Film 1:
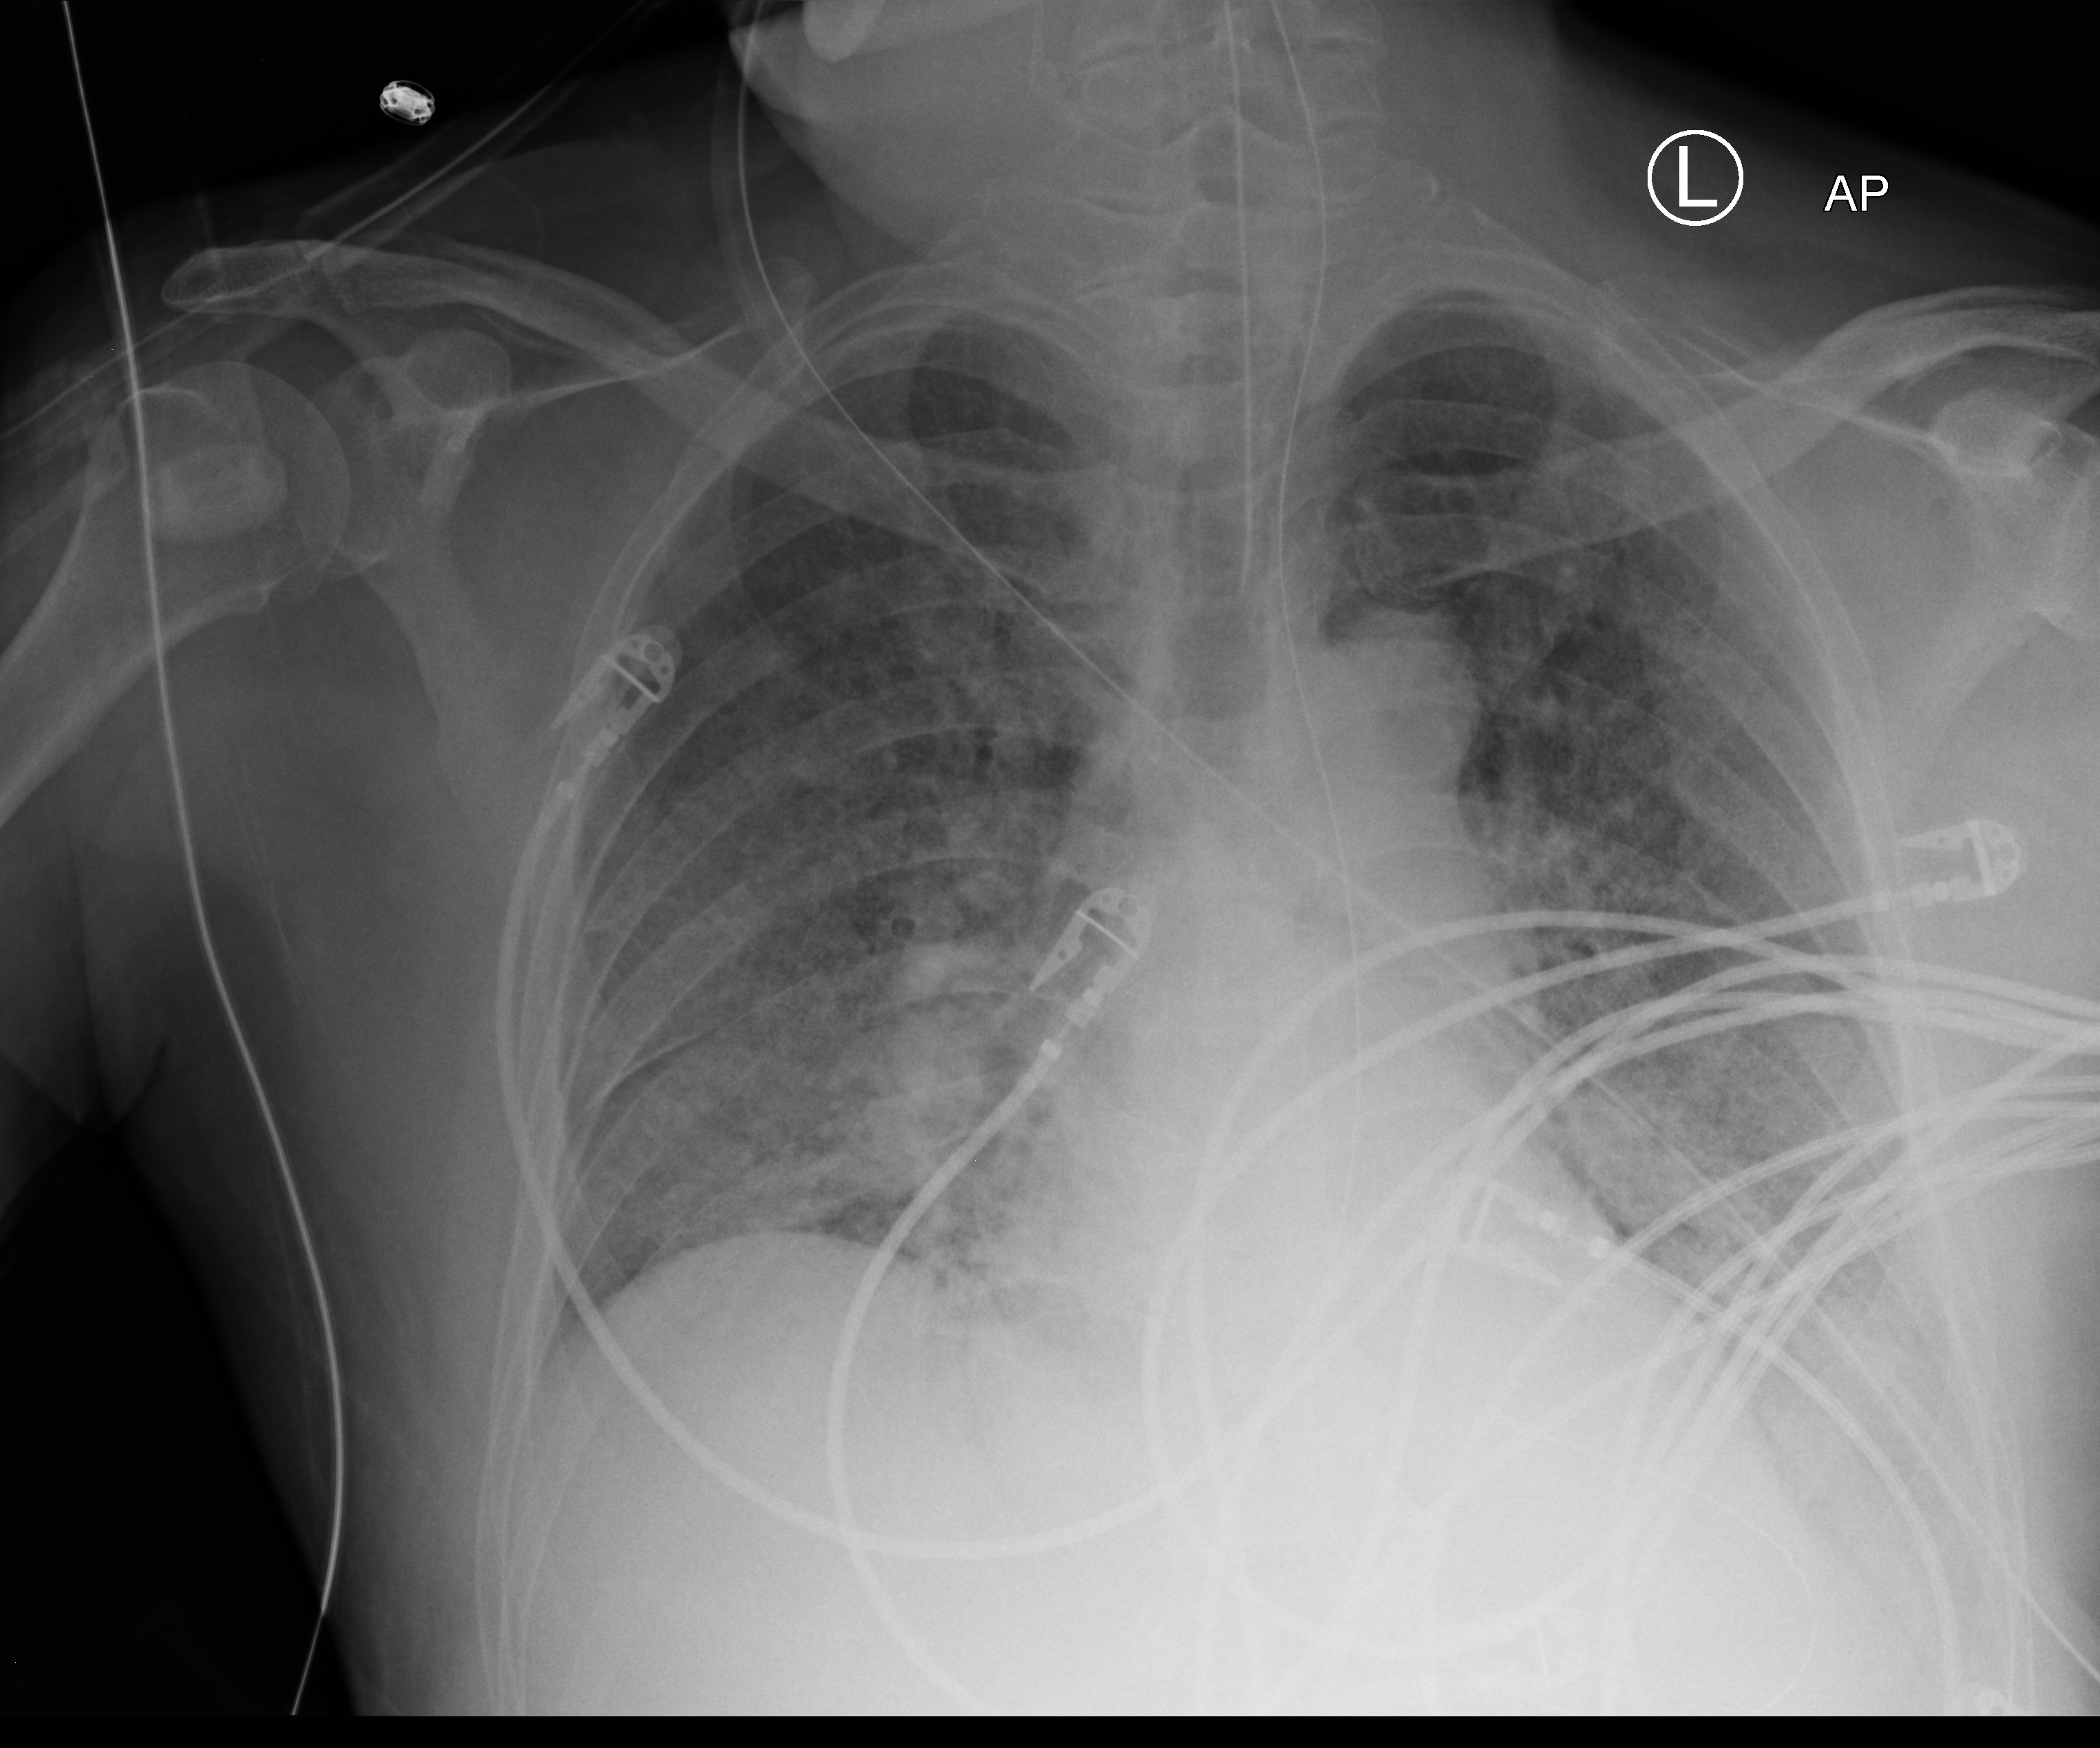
Chest X-ray, frontal view.
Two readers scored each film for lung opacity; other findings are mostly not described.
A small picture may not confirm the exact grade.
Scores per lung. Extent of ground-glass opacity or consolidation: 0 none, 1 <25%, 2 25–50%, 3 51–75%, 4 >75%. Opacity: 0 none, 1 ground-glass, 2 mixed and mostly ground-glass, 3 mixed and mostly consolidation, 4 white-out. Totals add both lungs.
Reader 1: extent right 4, left 3 (total 7); opacity right 1, left 1 (total 2).
Reader 2: extent right 3, left 3 (total 6); opacity right 1, left 2 (total 3).
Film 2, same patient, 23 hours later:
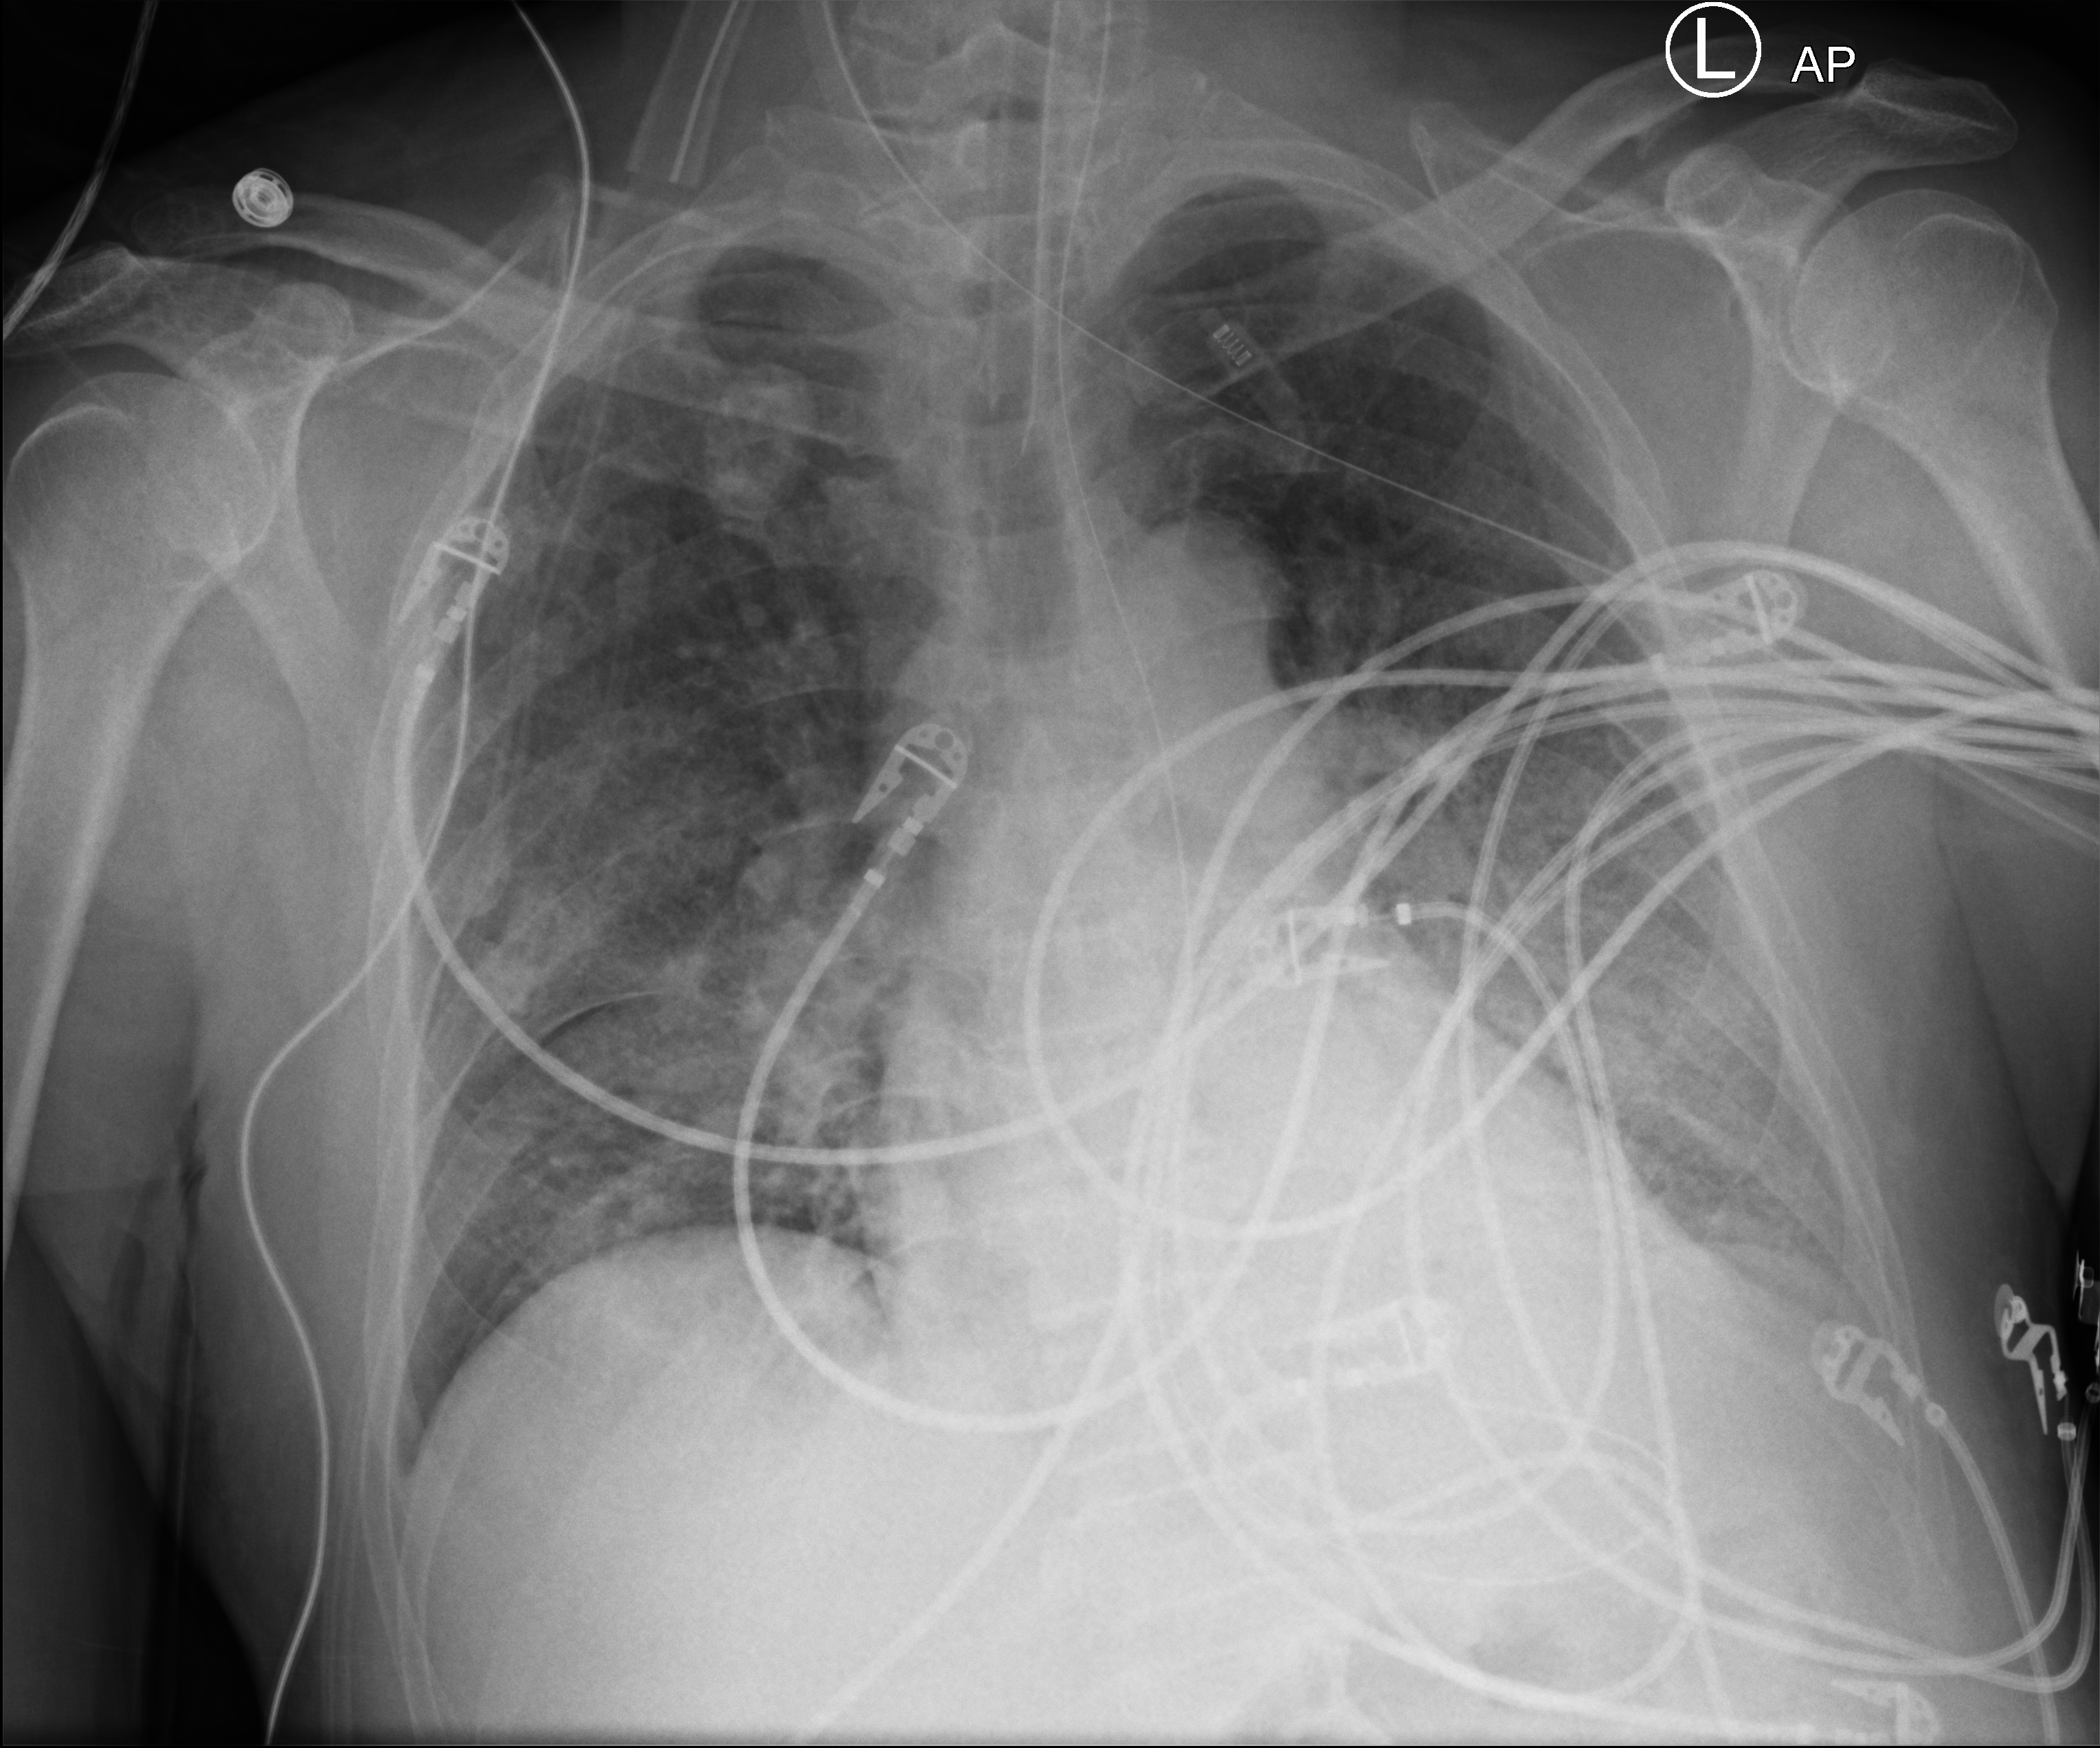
Reader 1: extent right 4, left 3 (total 7); opacity right 1, left 1 (total 2).
Reader 2: extent right 3, left 3 (total 6); opacity right 2, left 2 (total 4).
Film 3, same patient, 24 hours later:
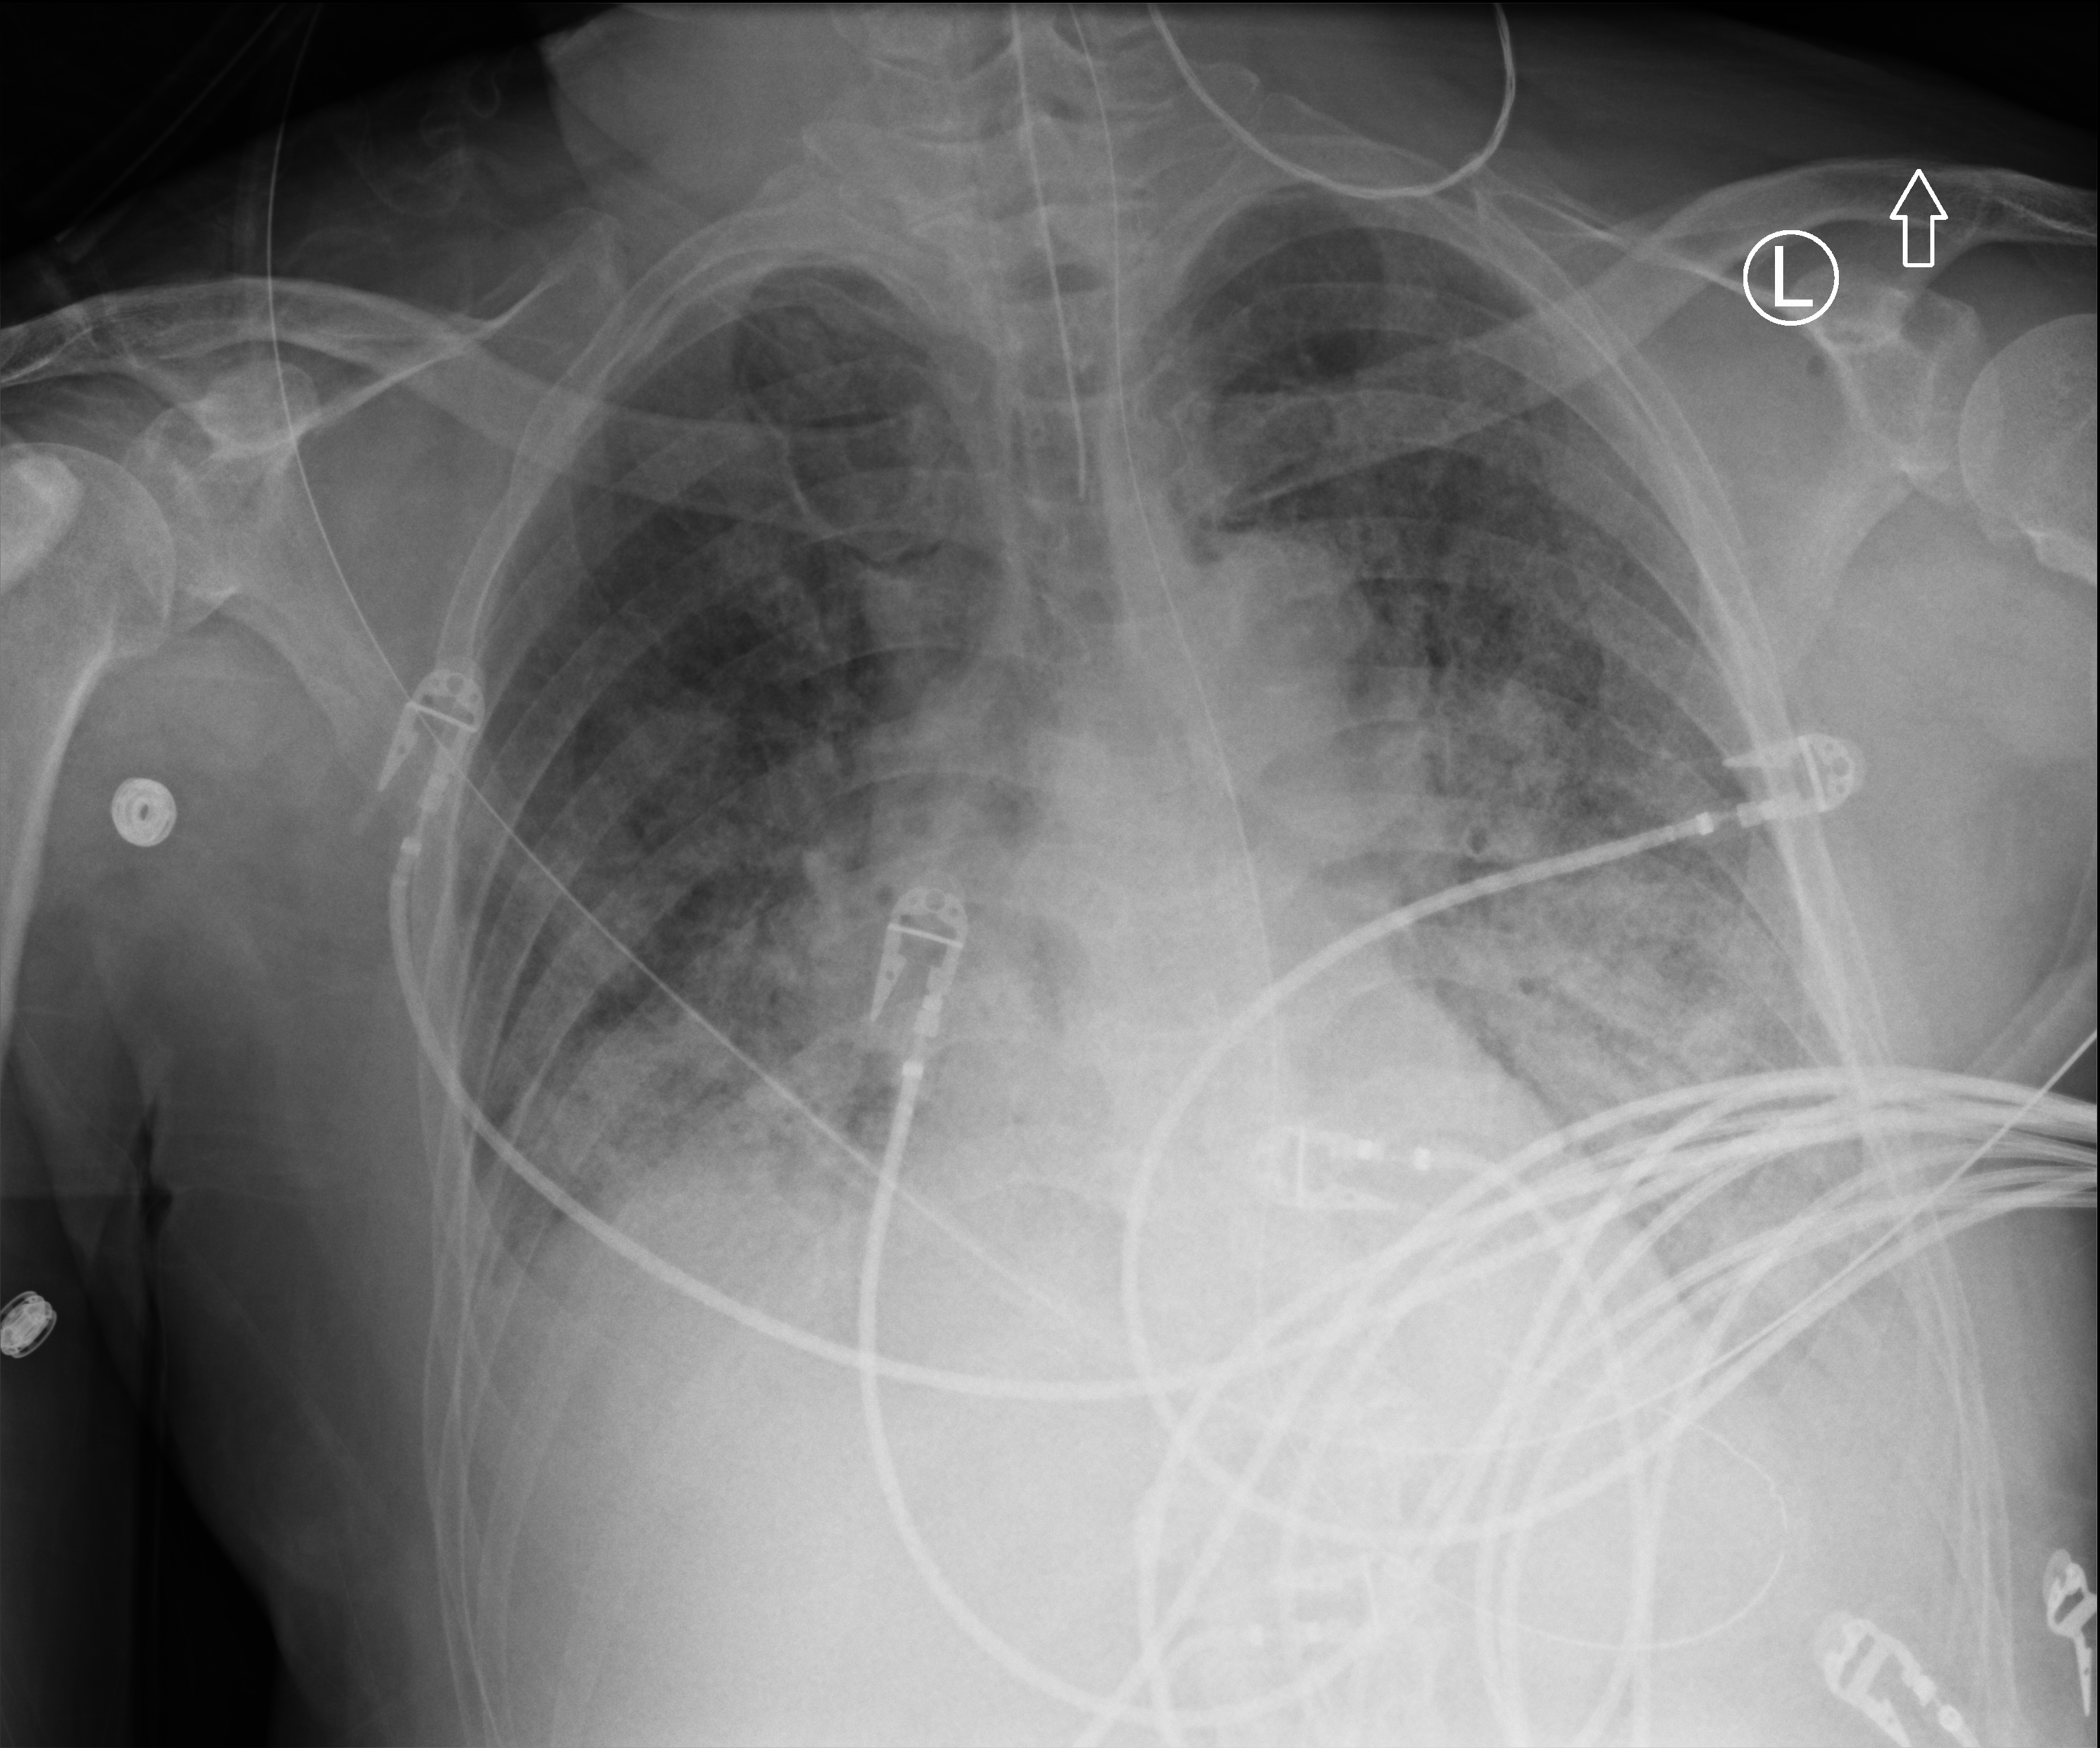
Reader 1: extent right 4, left 4 (total 8); opacity right 1, left 3 (total 4).
Reader 2: extent right 3, left 3 (total 6); opacity right 2, left 3 (total 5).
Mean total extent rose from 6.5 of 8 on the first film to 7 on the last.